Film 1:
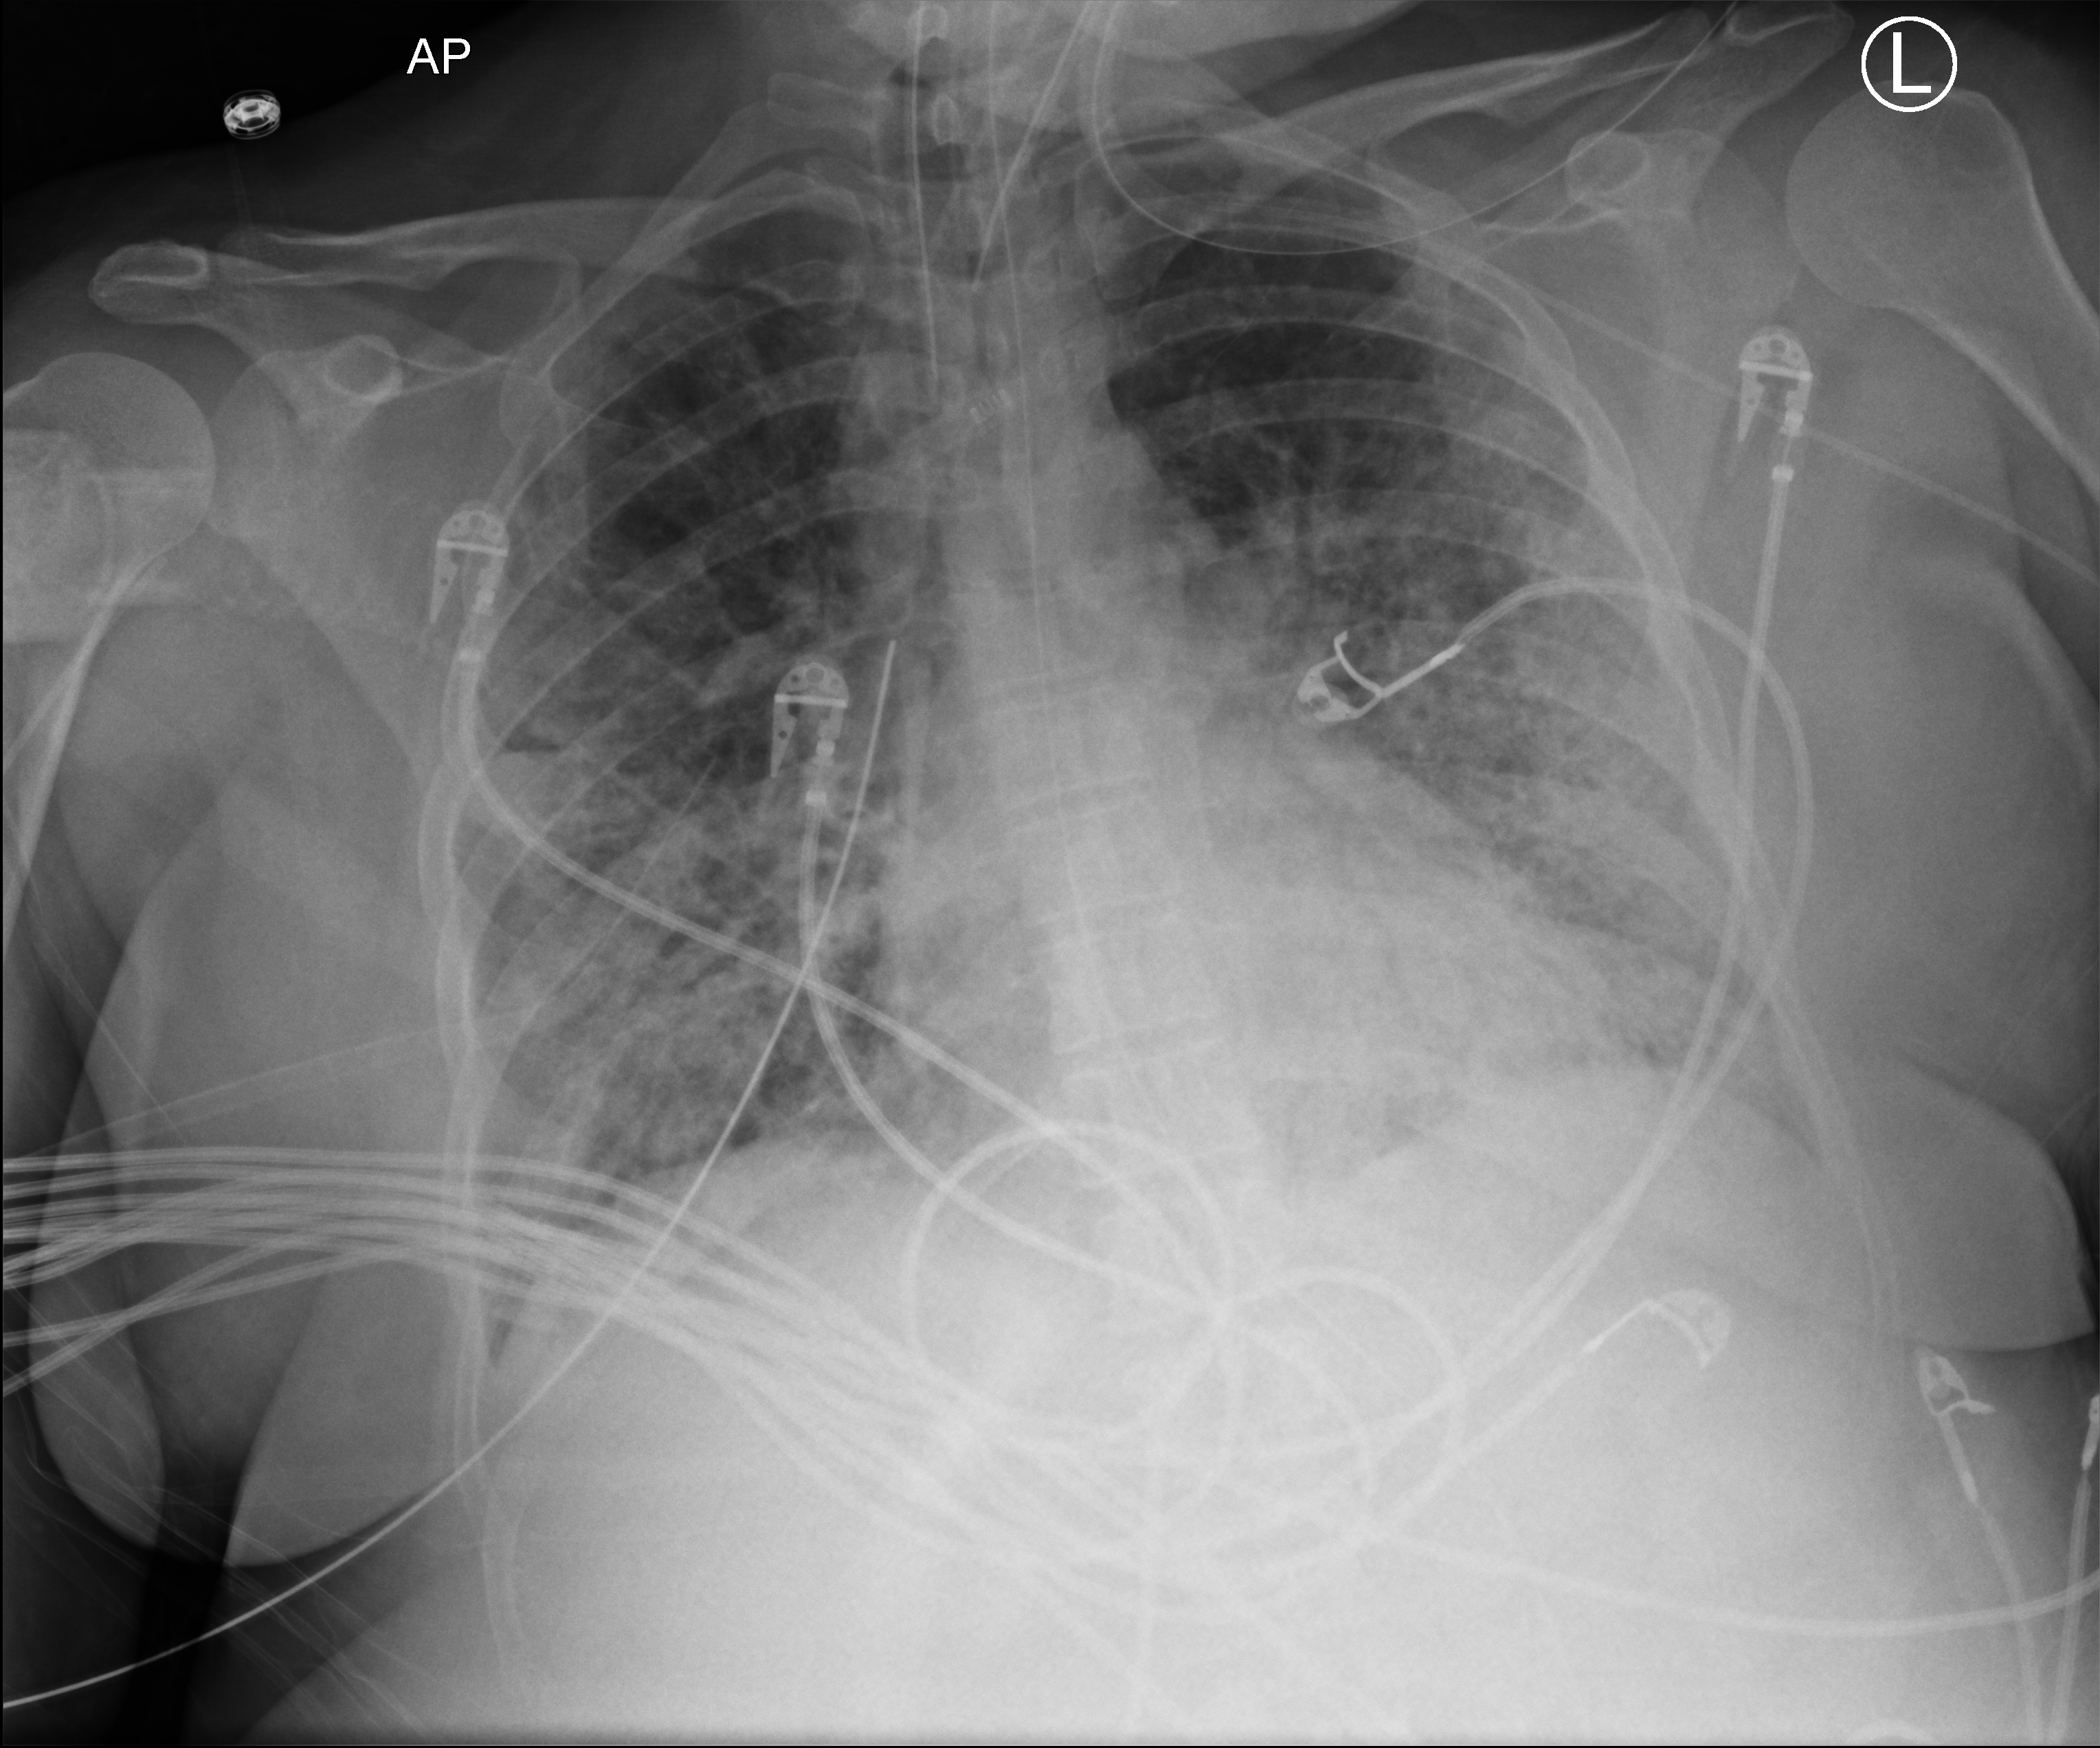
Frontal chest radiograph.
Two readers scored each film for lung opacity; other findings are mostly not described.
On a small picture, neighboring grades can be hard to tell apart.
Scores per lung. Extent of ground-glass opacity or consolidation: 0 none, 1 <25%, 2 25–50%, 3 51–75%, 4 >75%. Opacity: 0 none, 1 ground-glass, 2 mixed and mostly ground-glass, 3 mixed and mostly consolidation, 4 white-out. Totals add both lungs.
{"reads": [{"right_extent": 4, "right_opacity": 2, "left_extent": 4, "left_opacity": 2}, {"right_extent": 3, "right_opacity": 2, "left_extent": 3, "left_opacity": 2}]}
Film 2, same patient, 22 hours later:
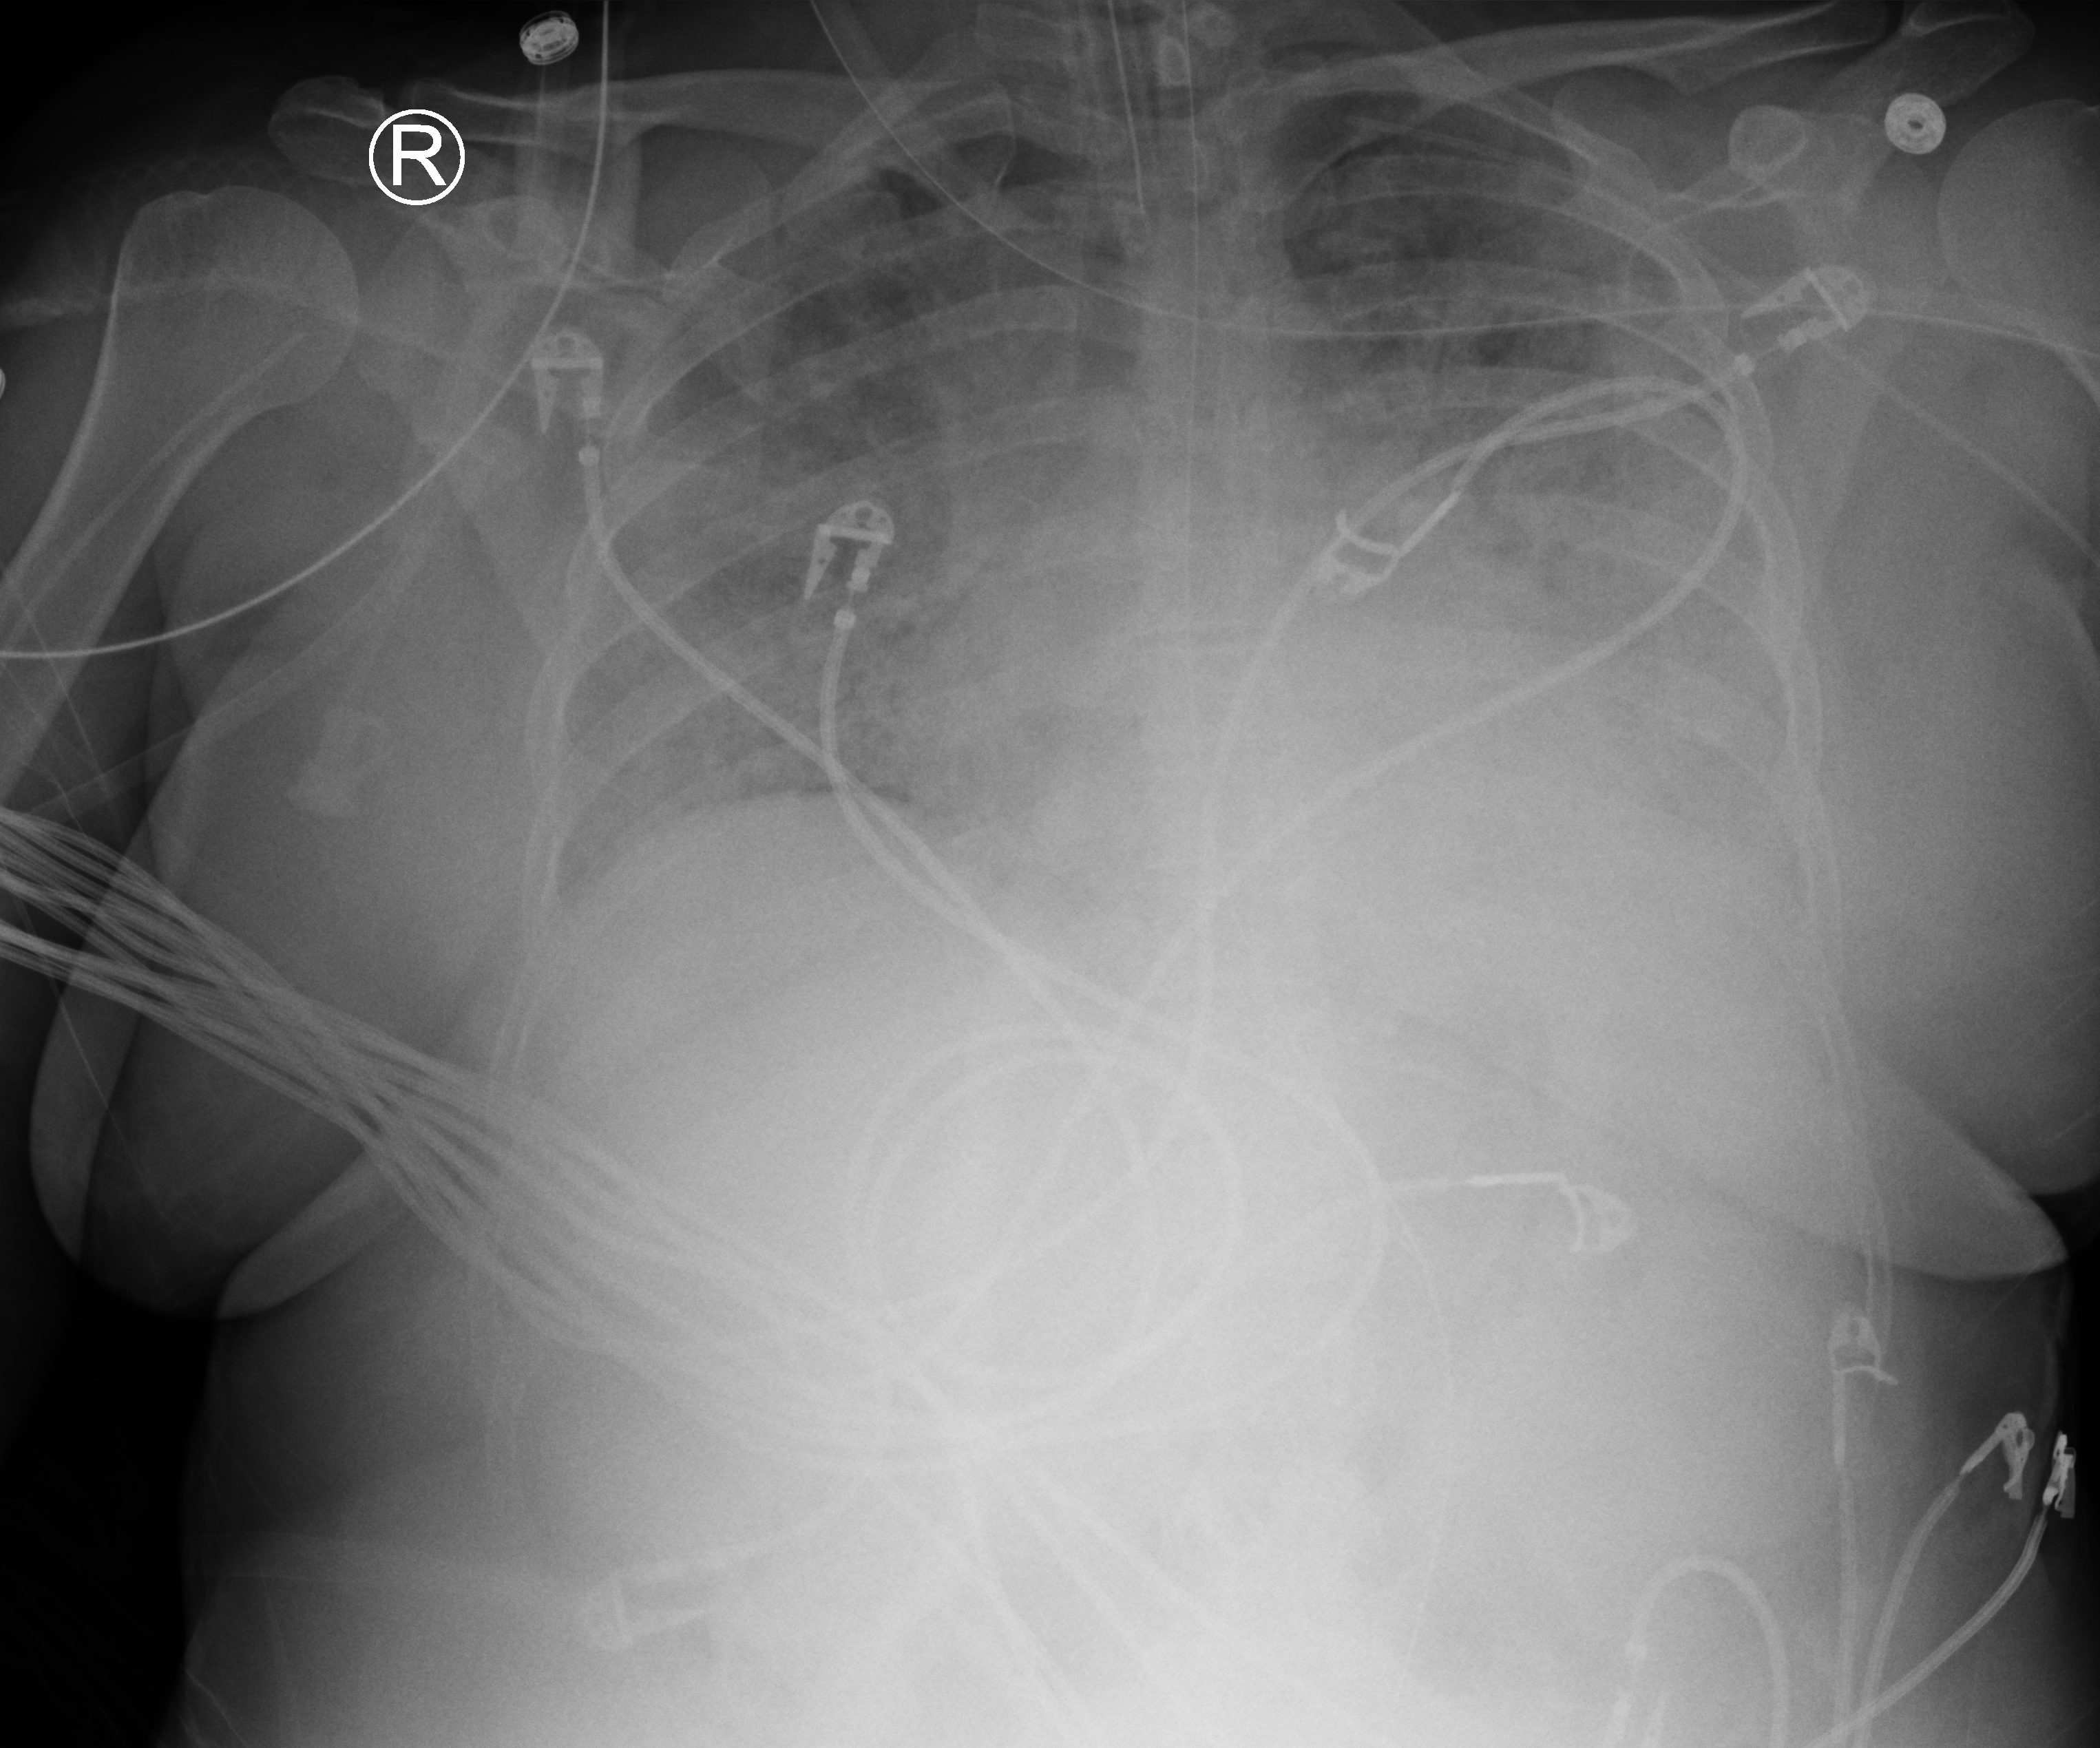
{"reads": [{"right_extent": 4, "right_opacity": 3, "left_extent": 4, "left_opacity": 2}, {"right_extent": 4, "right_opacity": 2, "left_extent": 4, "left_opacity": 2}]}
Mean total extent rose from 7 of 8 on the first film to 8 on the last.